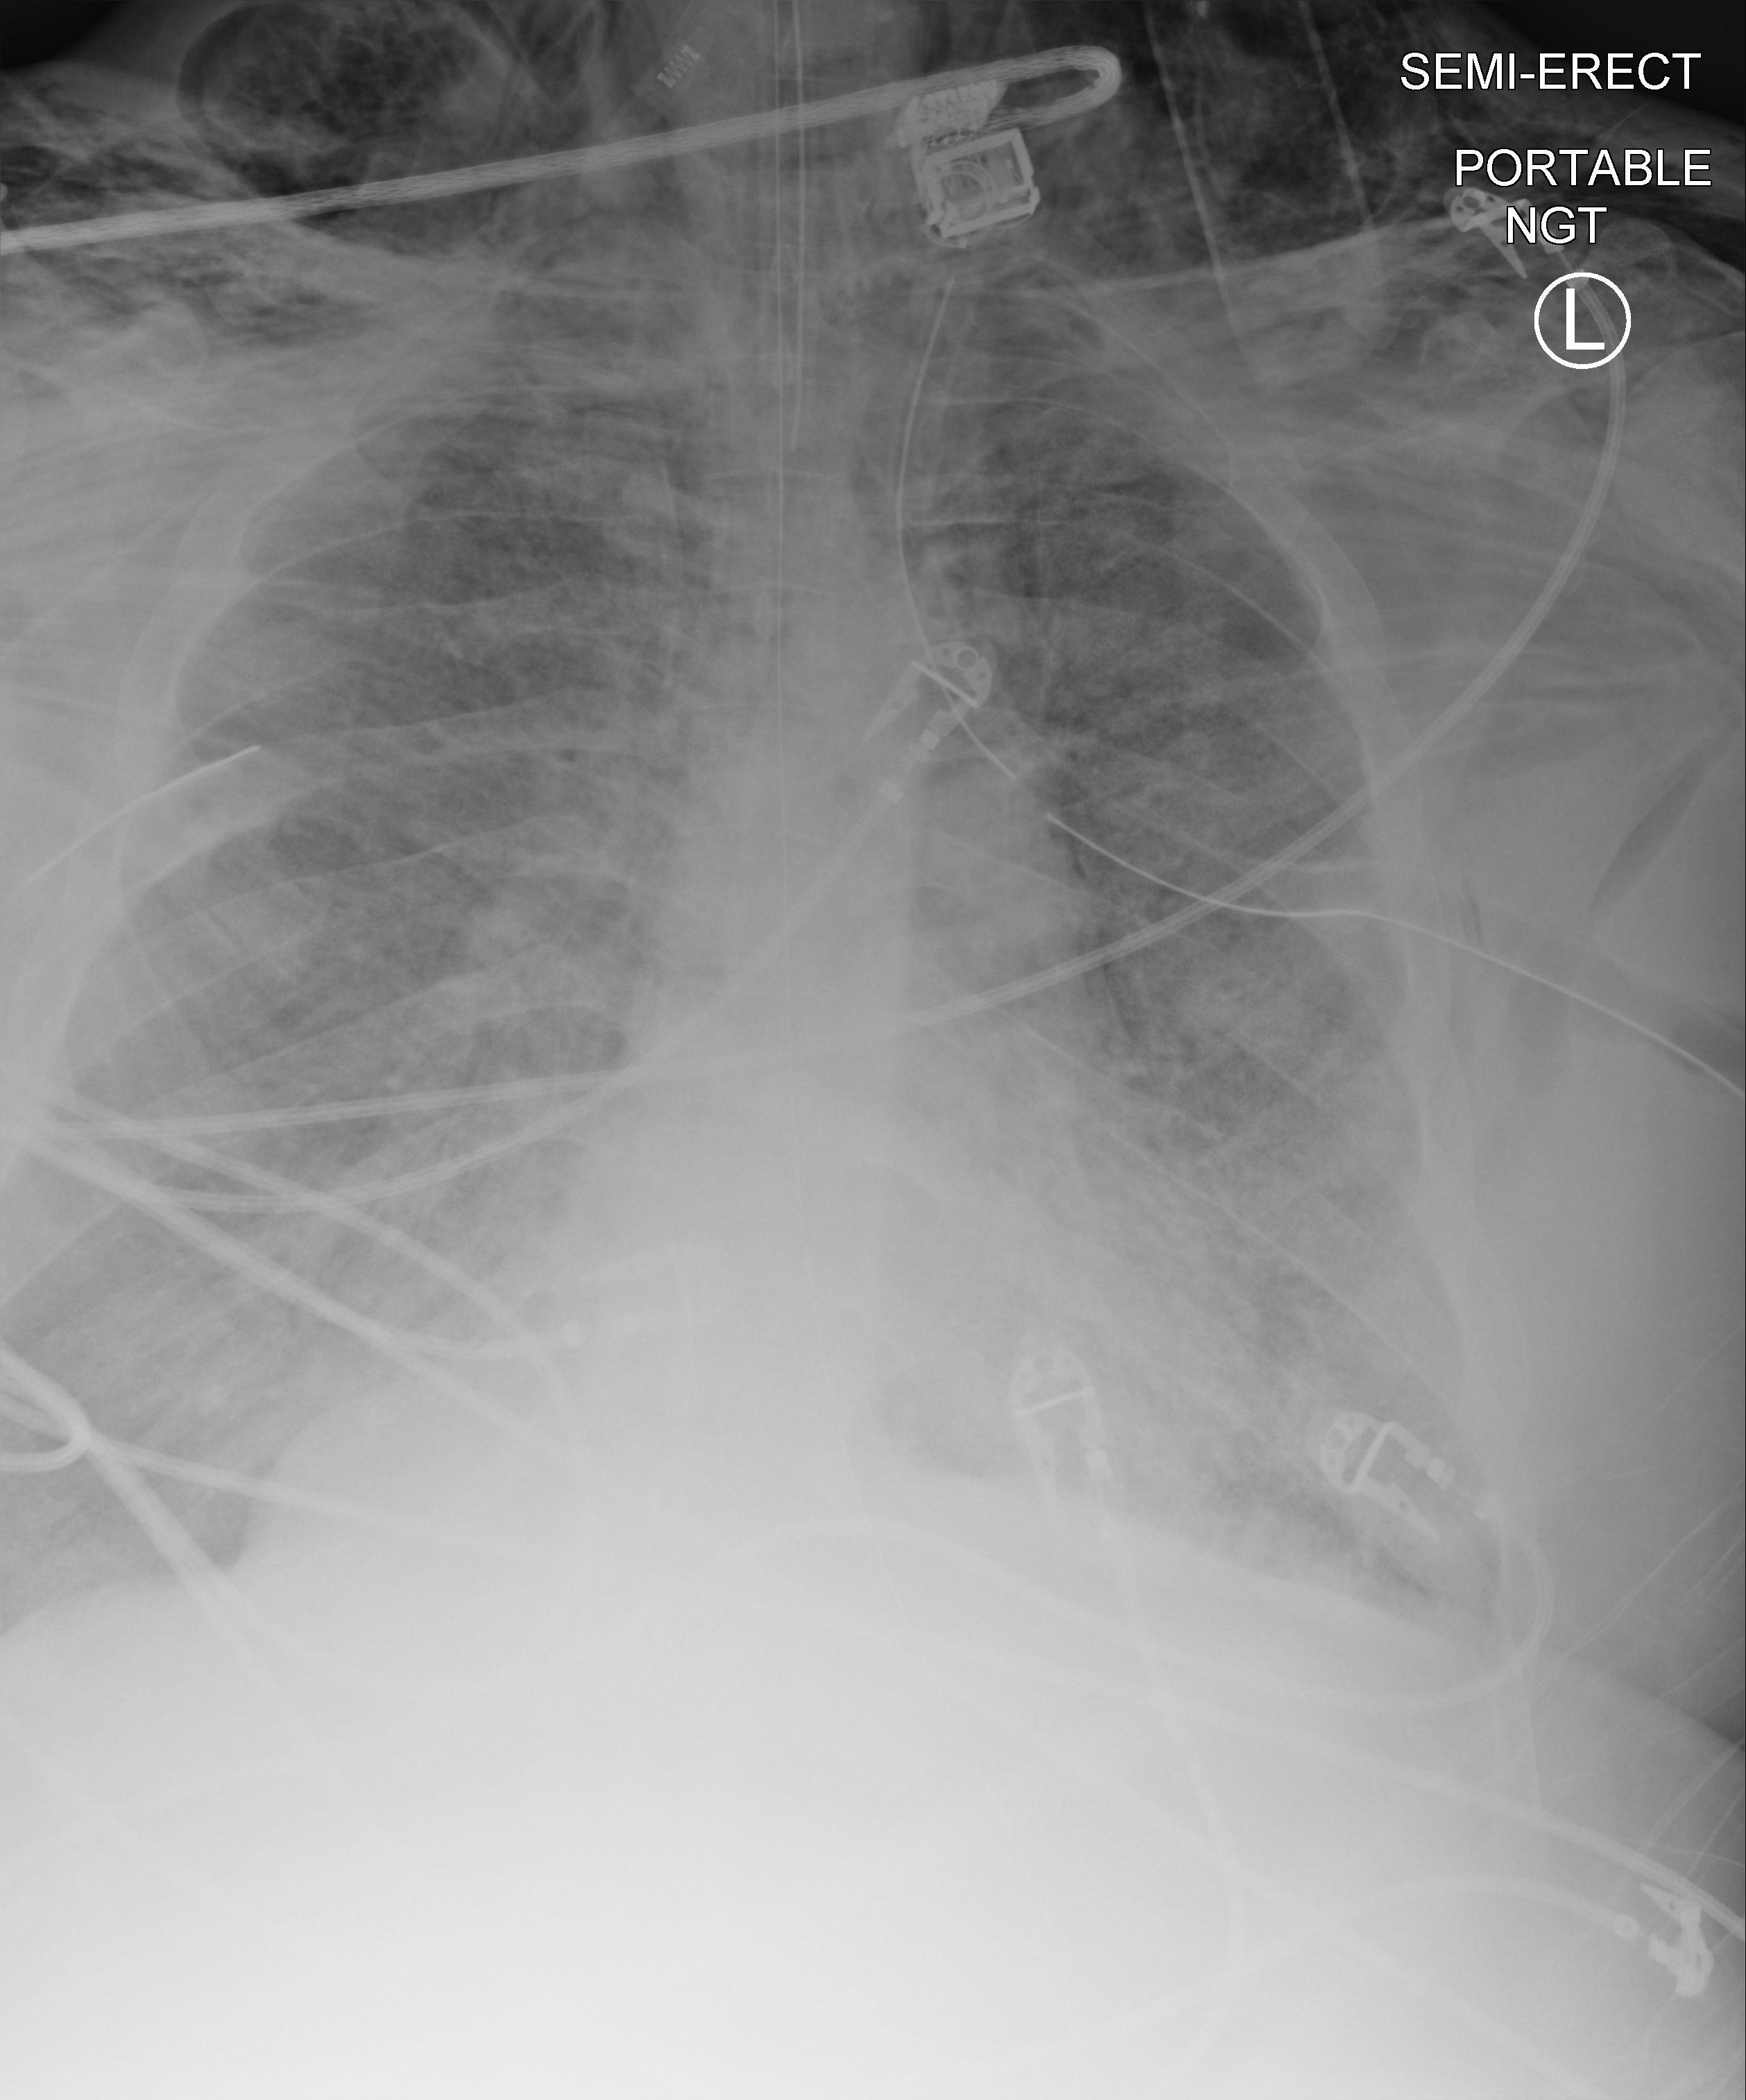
Frontal chest radiograph.
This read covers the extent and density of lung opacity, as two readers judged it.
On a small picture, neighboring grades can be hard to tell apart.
Right lung: mixed opacity, mostly ground-glass, involving over 75%. Left lung: mixed opacity, mostly ground-glass, involving over 75%.